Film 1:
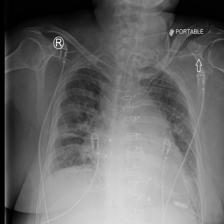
Chest X-ray, frontal view.
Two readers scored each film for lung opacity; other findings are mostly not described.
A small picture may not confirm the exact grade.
Right lung: one reader saw ground-glass opacity, involving 51–75%; the other saw mixed opacity, mostly ground-glass, involving 51–75%. Left lung: one reader saw ground-glass opacity, involving 51–75%; the other saw mixed opacity, mostly ground-glass, involving over 75%.
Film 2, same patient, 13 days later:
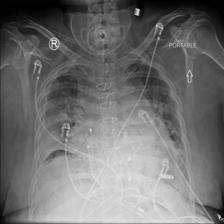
Right lung: mixed opacity, mostly consolidation, involving 51–75%. Left lung: mixed opacity, mostly ground-glass, involving 25–75% (readers differ).
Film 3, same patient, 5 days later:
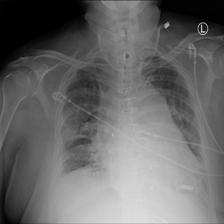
Right lung: one reader saw ground-glass opacity, involving 25–50%; the other saw mixed opacity, mostly ground-glass, involving 51–75%. Left lung: mixed opacity, mostly ground-glass, involving 25–75% (readers differ).
Mean total extent fell from 6.5 of 8 on the first film to 5 on the last.